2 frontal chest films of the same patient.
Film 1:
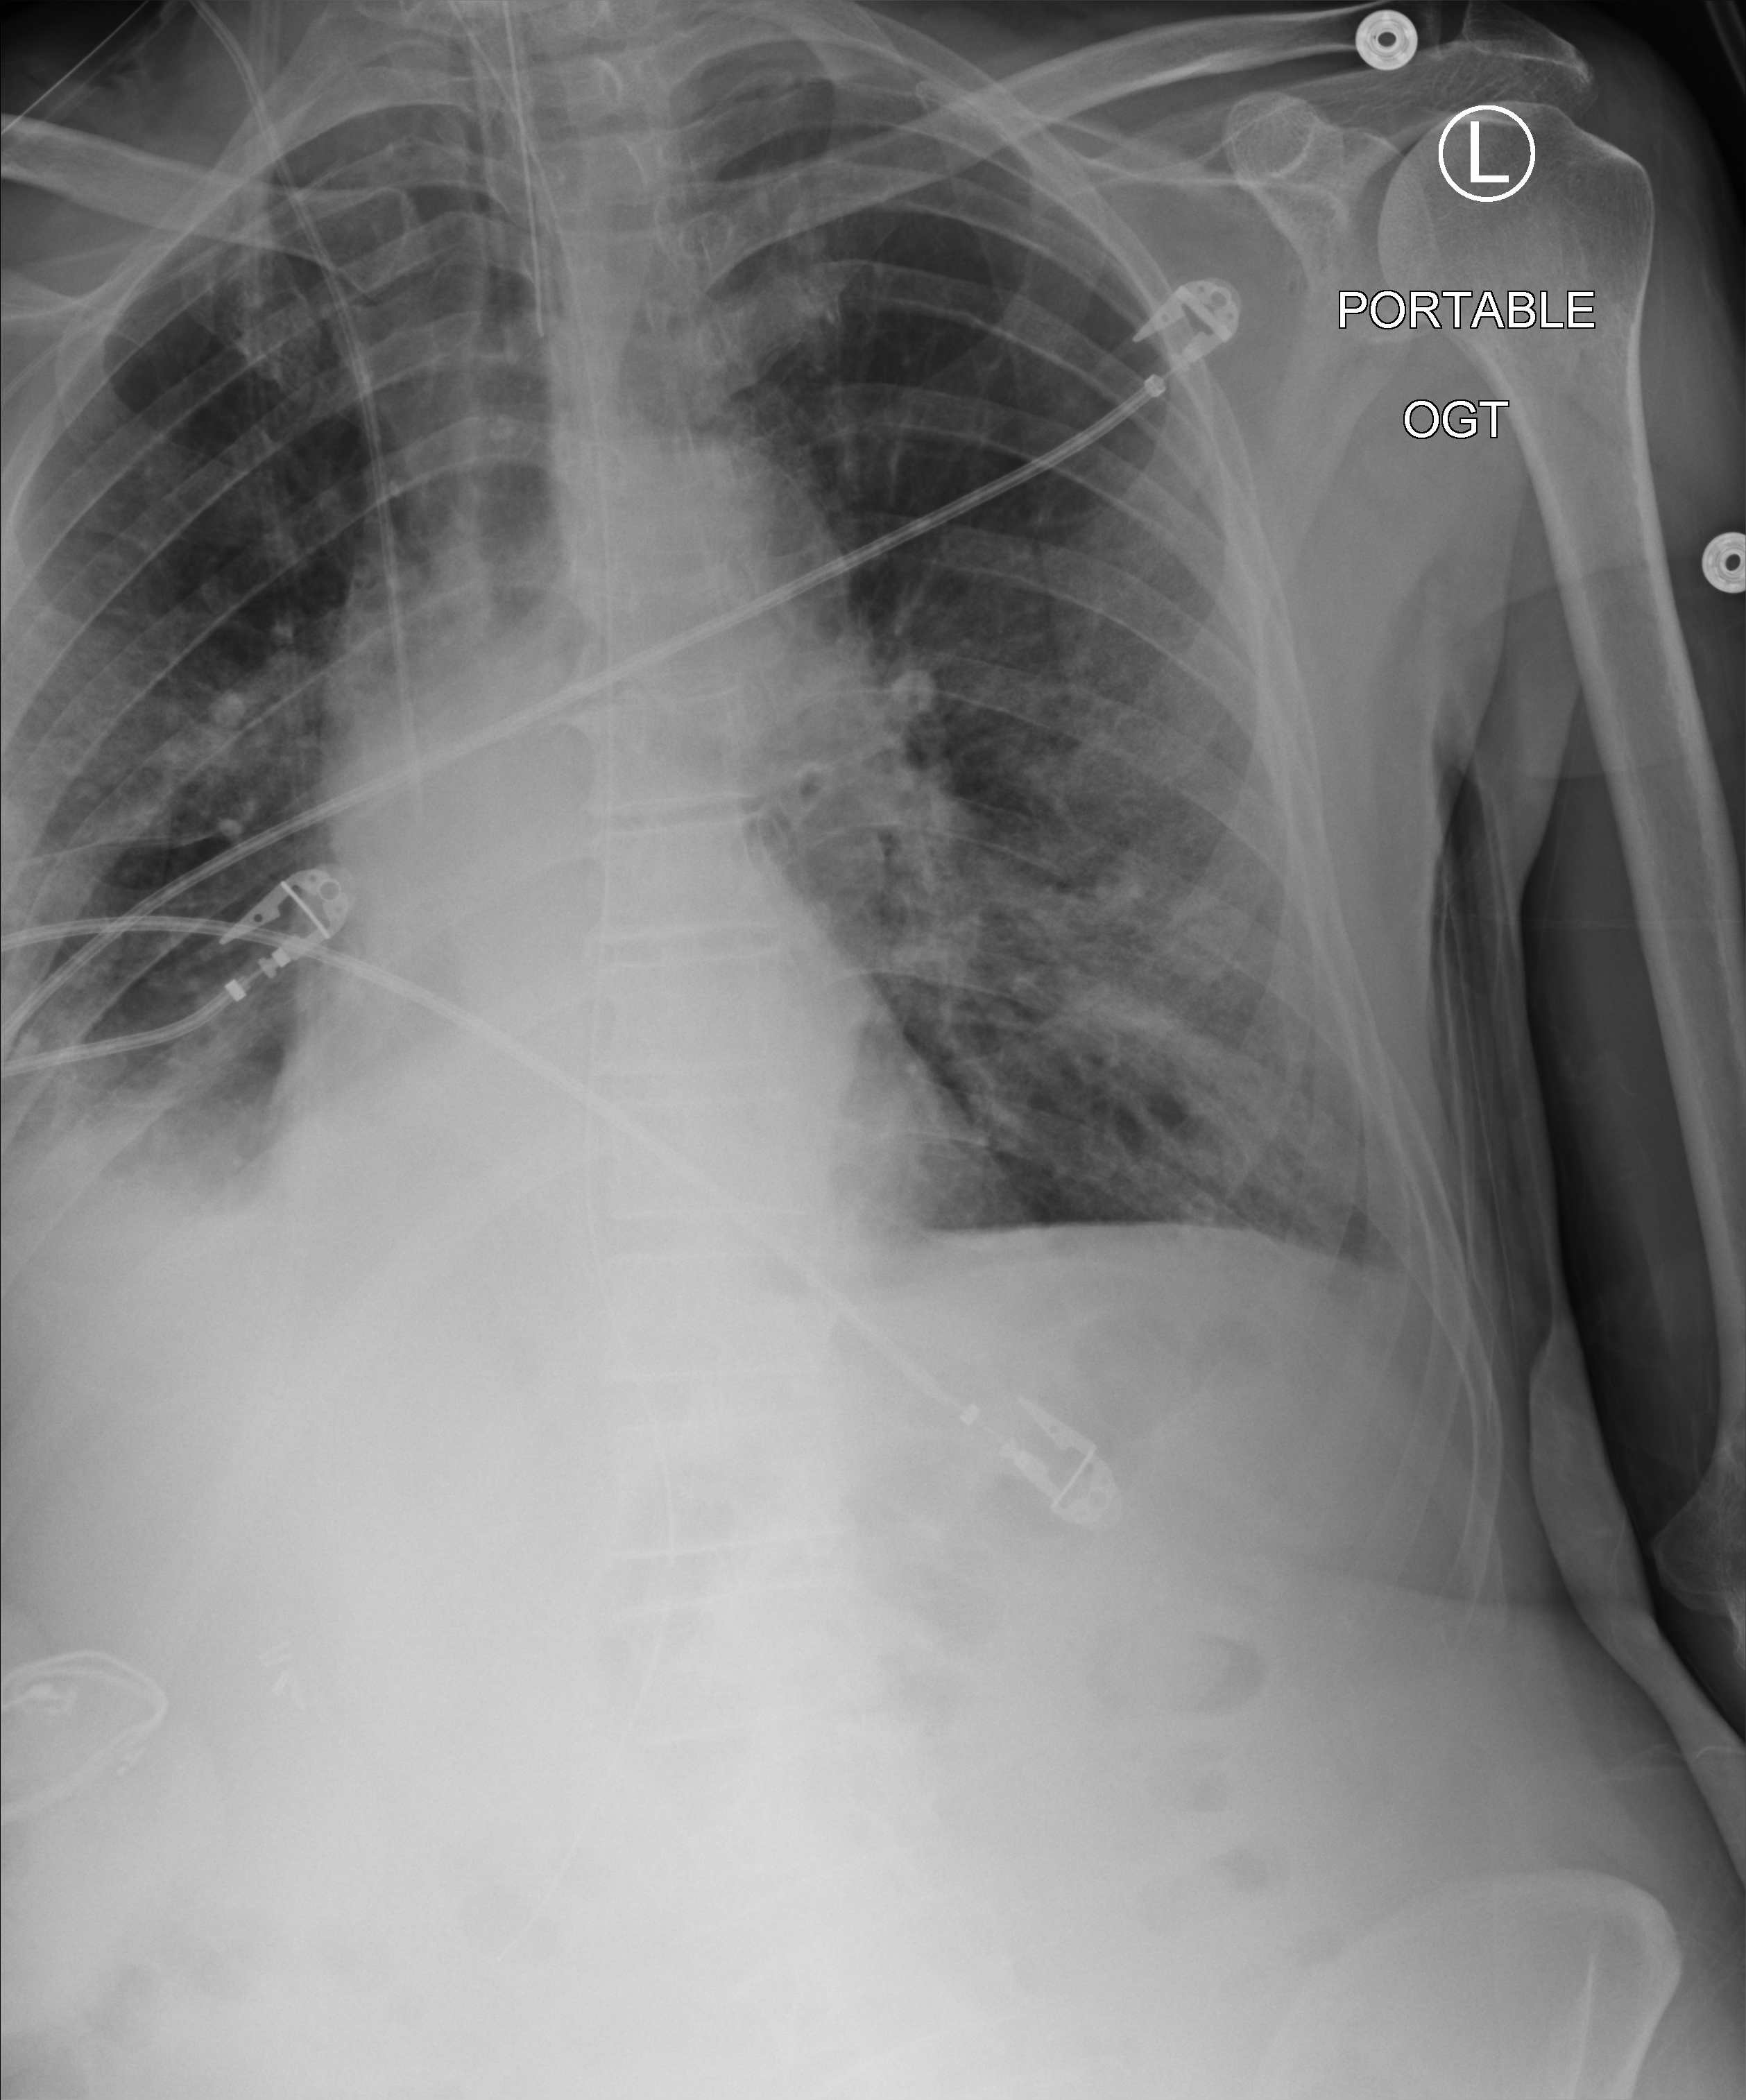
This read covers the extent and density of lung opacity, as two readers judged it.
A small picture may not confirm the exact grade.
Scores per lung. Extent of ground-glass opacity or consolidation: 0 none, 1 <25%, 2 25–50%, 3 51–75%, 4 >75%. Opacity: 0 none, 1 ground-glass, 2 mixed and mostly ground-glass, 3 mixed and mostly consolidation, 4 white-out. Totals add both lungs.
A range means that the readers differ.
Right lung extent 2, opacity 1–2; left lung extent 1–2, opacity 1. Mean totals: extent 3.5 of 8, opacity 2.5 of 8.
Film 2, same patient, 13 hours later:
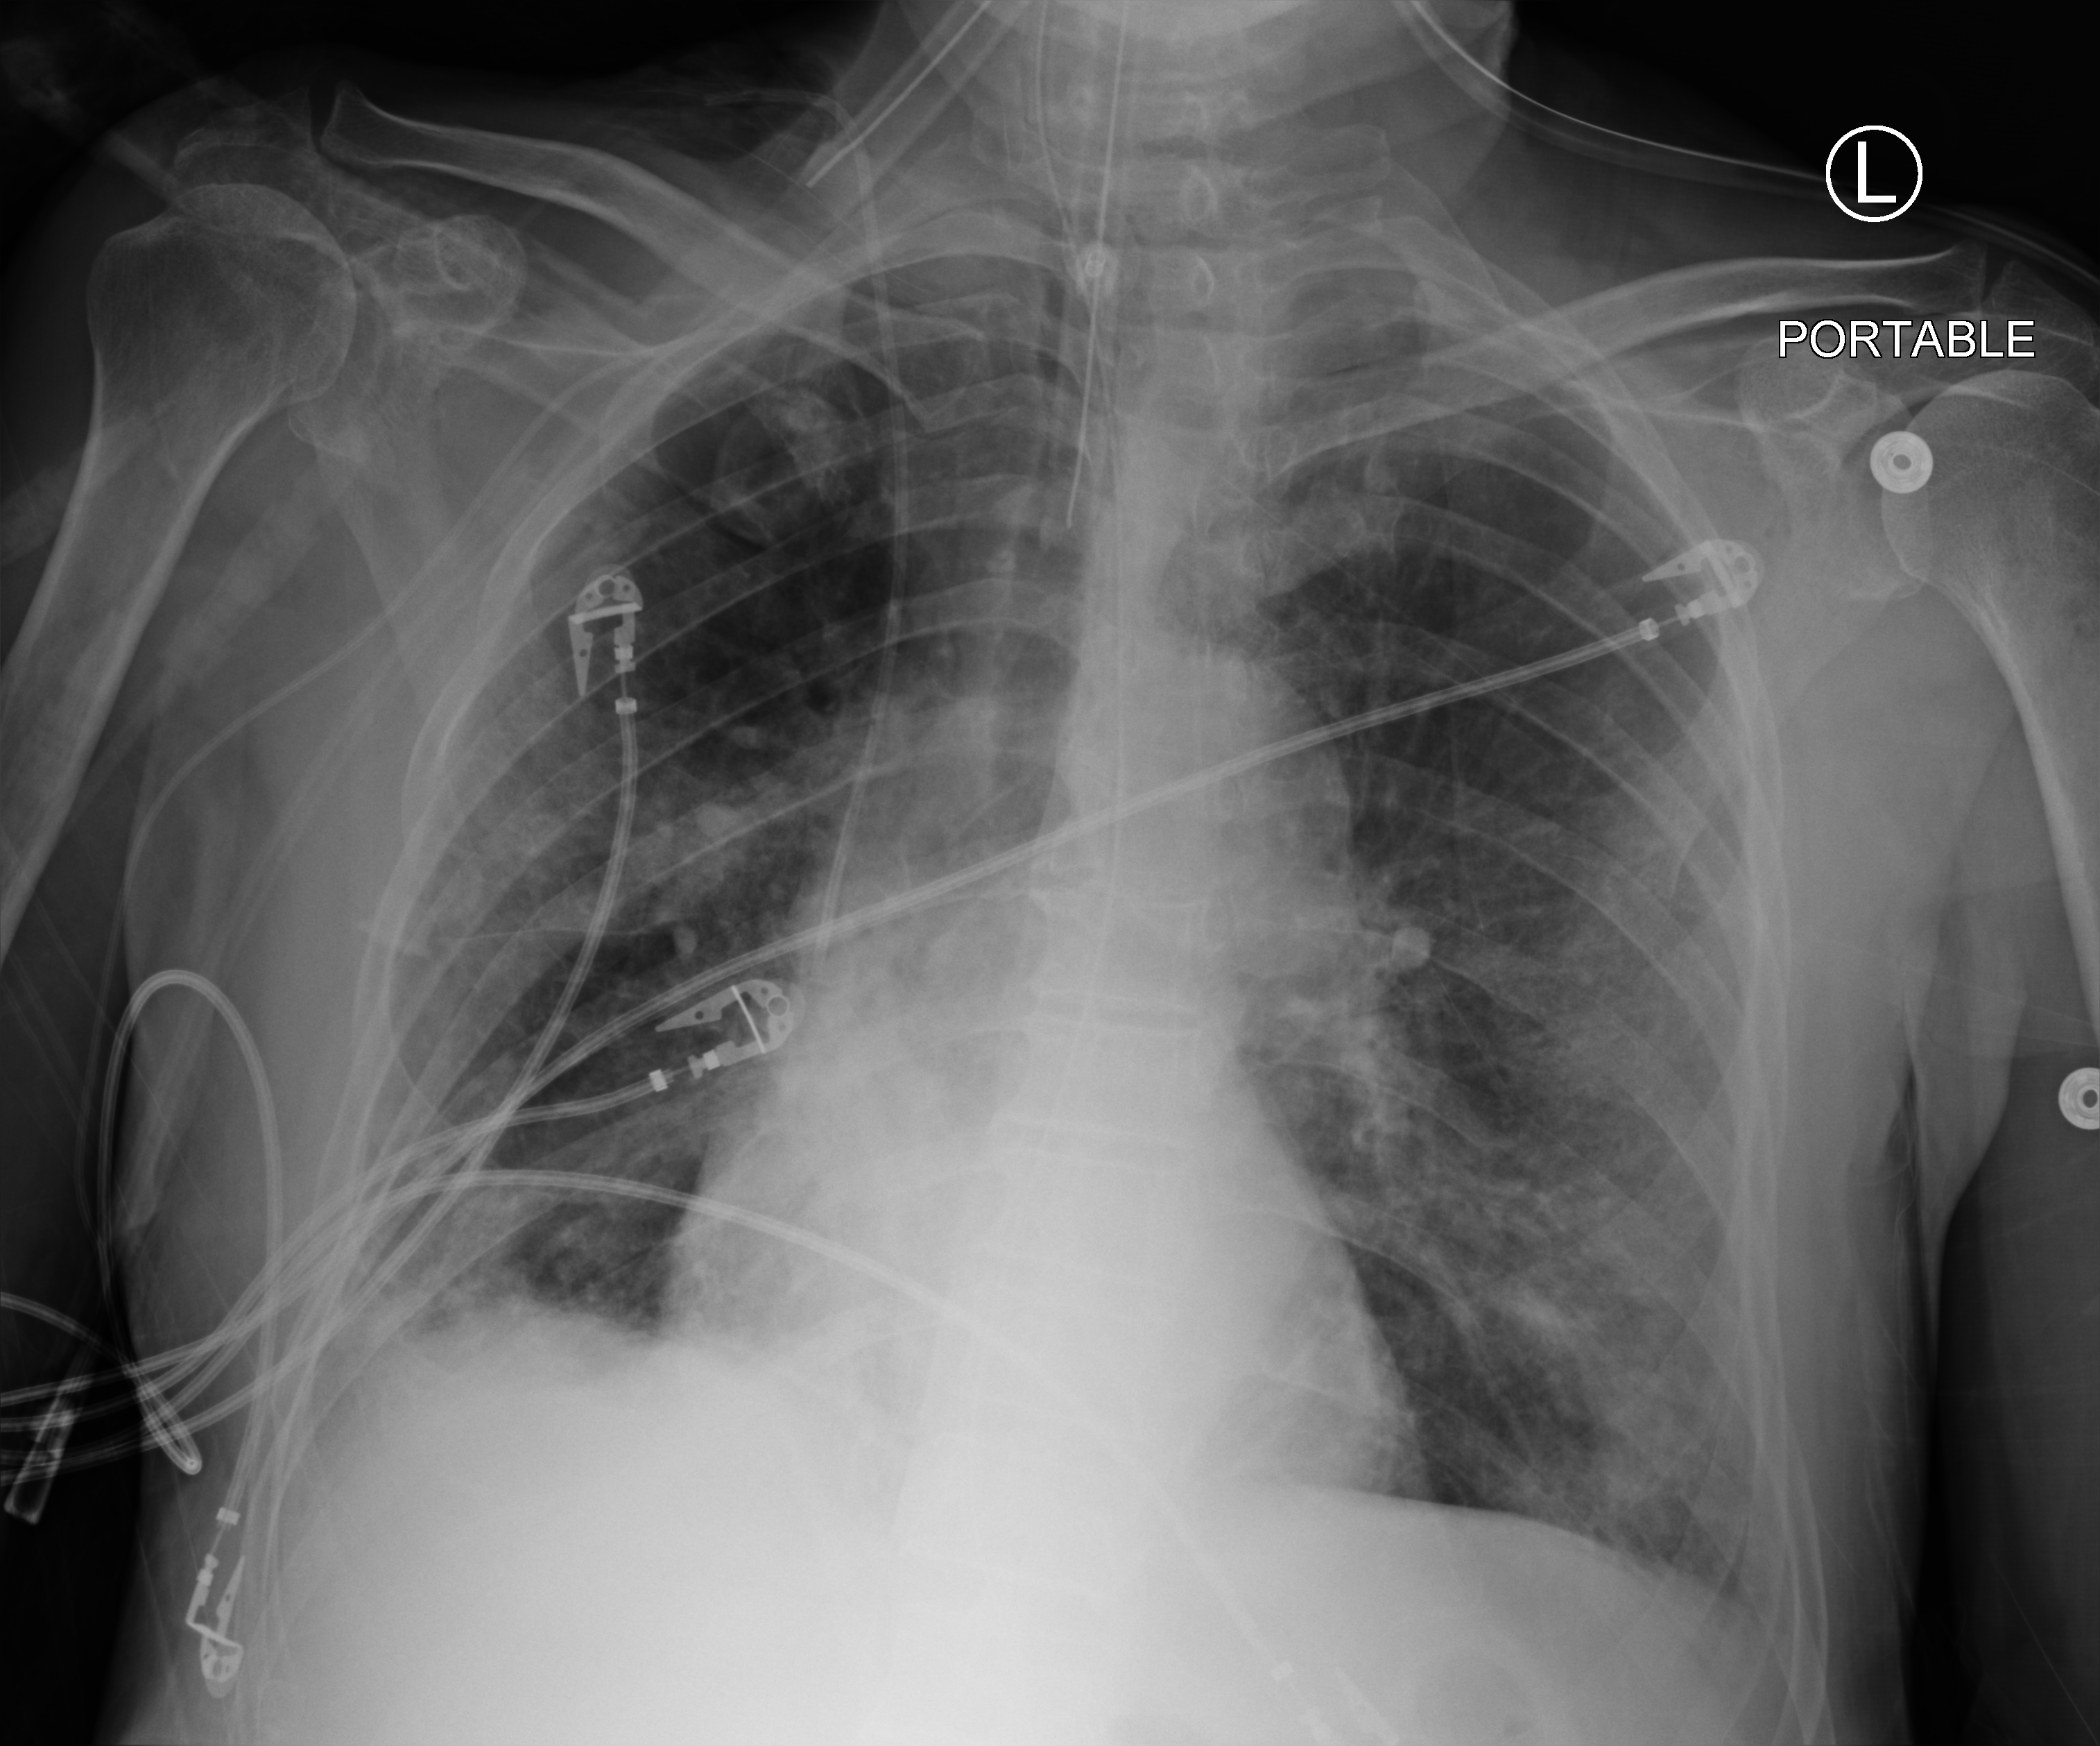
Right lung extent 2, opacity 1–2; left lung extent 2, opacity 1. Mean totals: extent 4 of 8, opacity 2.5 of 8.
Mean total extent rose from 3.5 of 8 on the first film to 4 on the last.